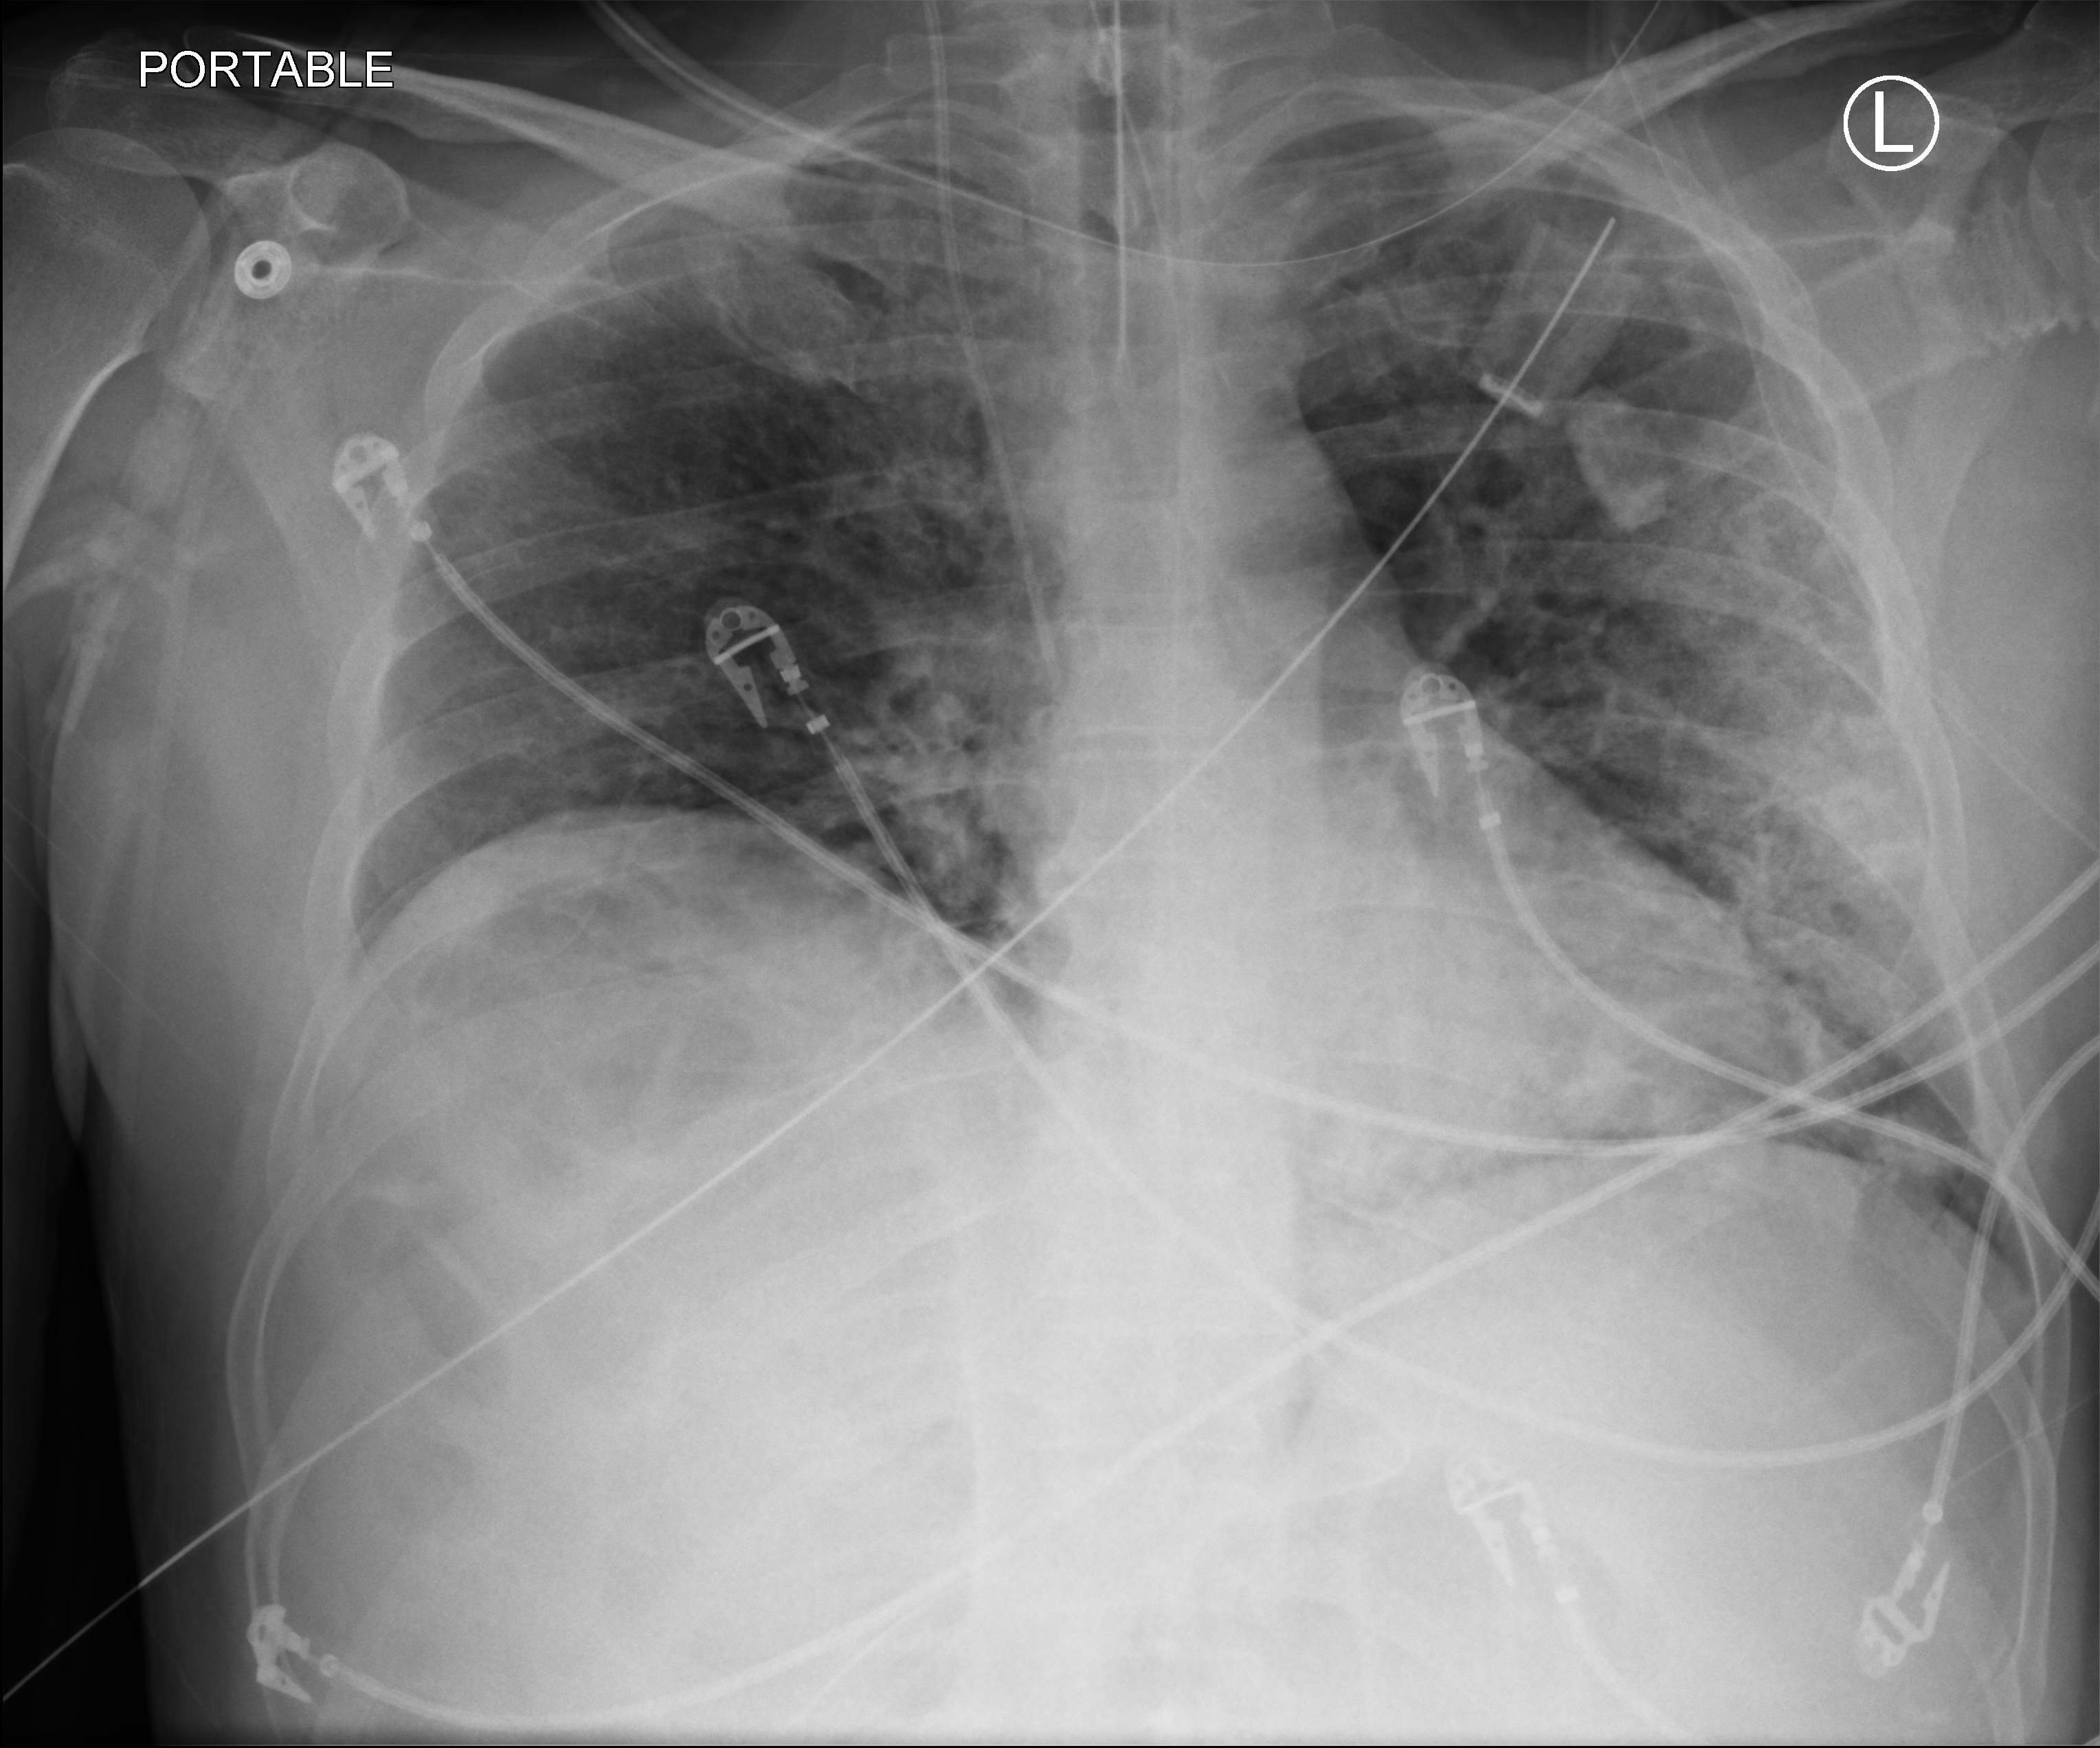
Chest X-ray, frontal view.
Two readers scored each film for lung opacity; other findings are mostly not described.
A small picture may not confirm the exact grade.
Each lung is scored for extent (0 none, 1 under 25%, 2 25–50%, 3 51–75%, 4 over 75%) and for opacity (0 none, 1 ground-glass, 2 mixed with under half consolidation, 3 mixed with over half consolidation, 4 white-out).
{"reads": [{"right_extent": 4, "right_opacity": 1, "left_extent": 3, "left_opacity": 2}, {"right_extent": 4, "right_opacity": 1, "left_extent": 3, "left_opacity": 2}]}